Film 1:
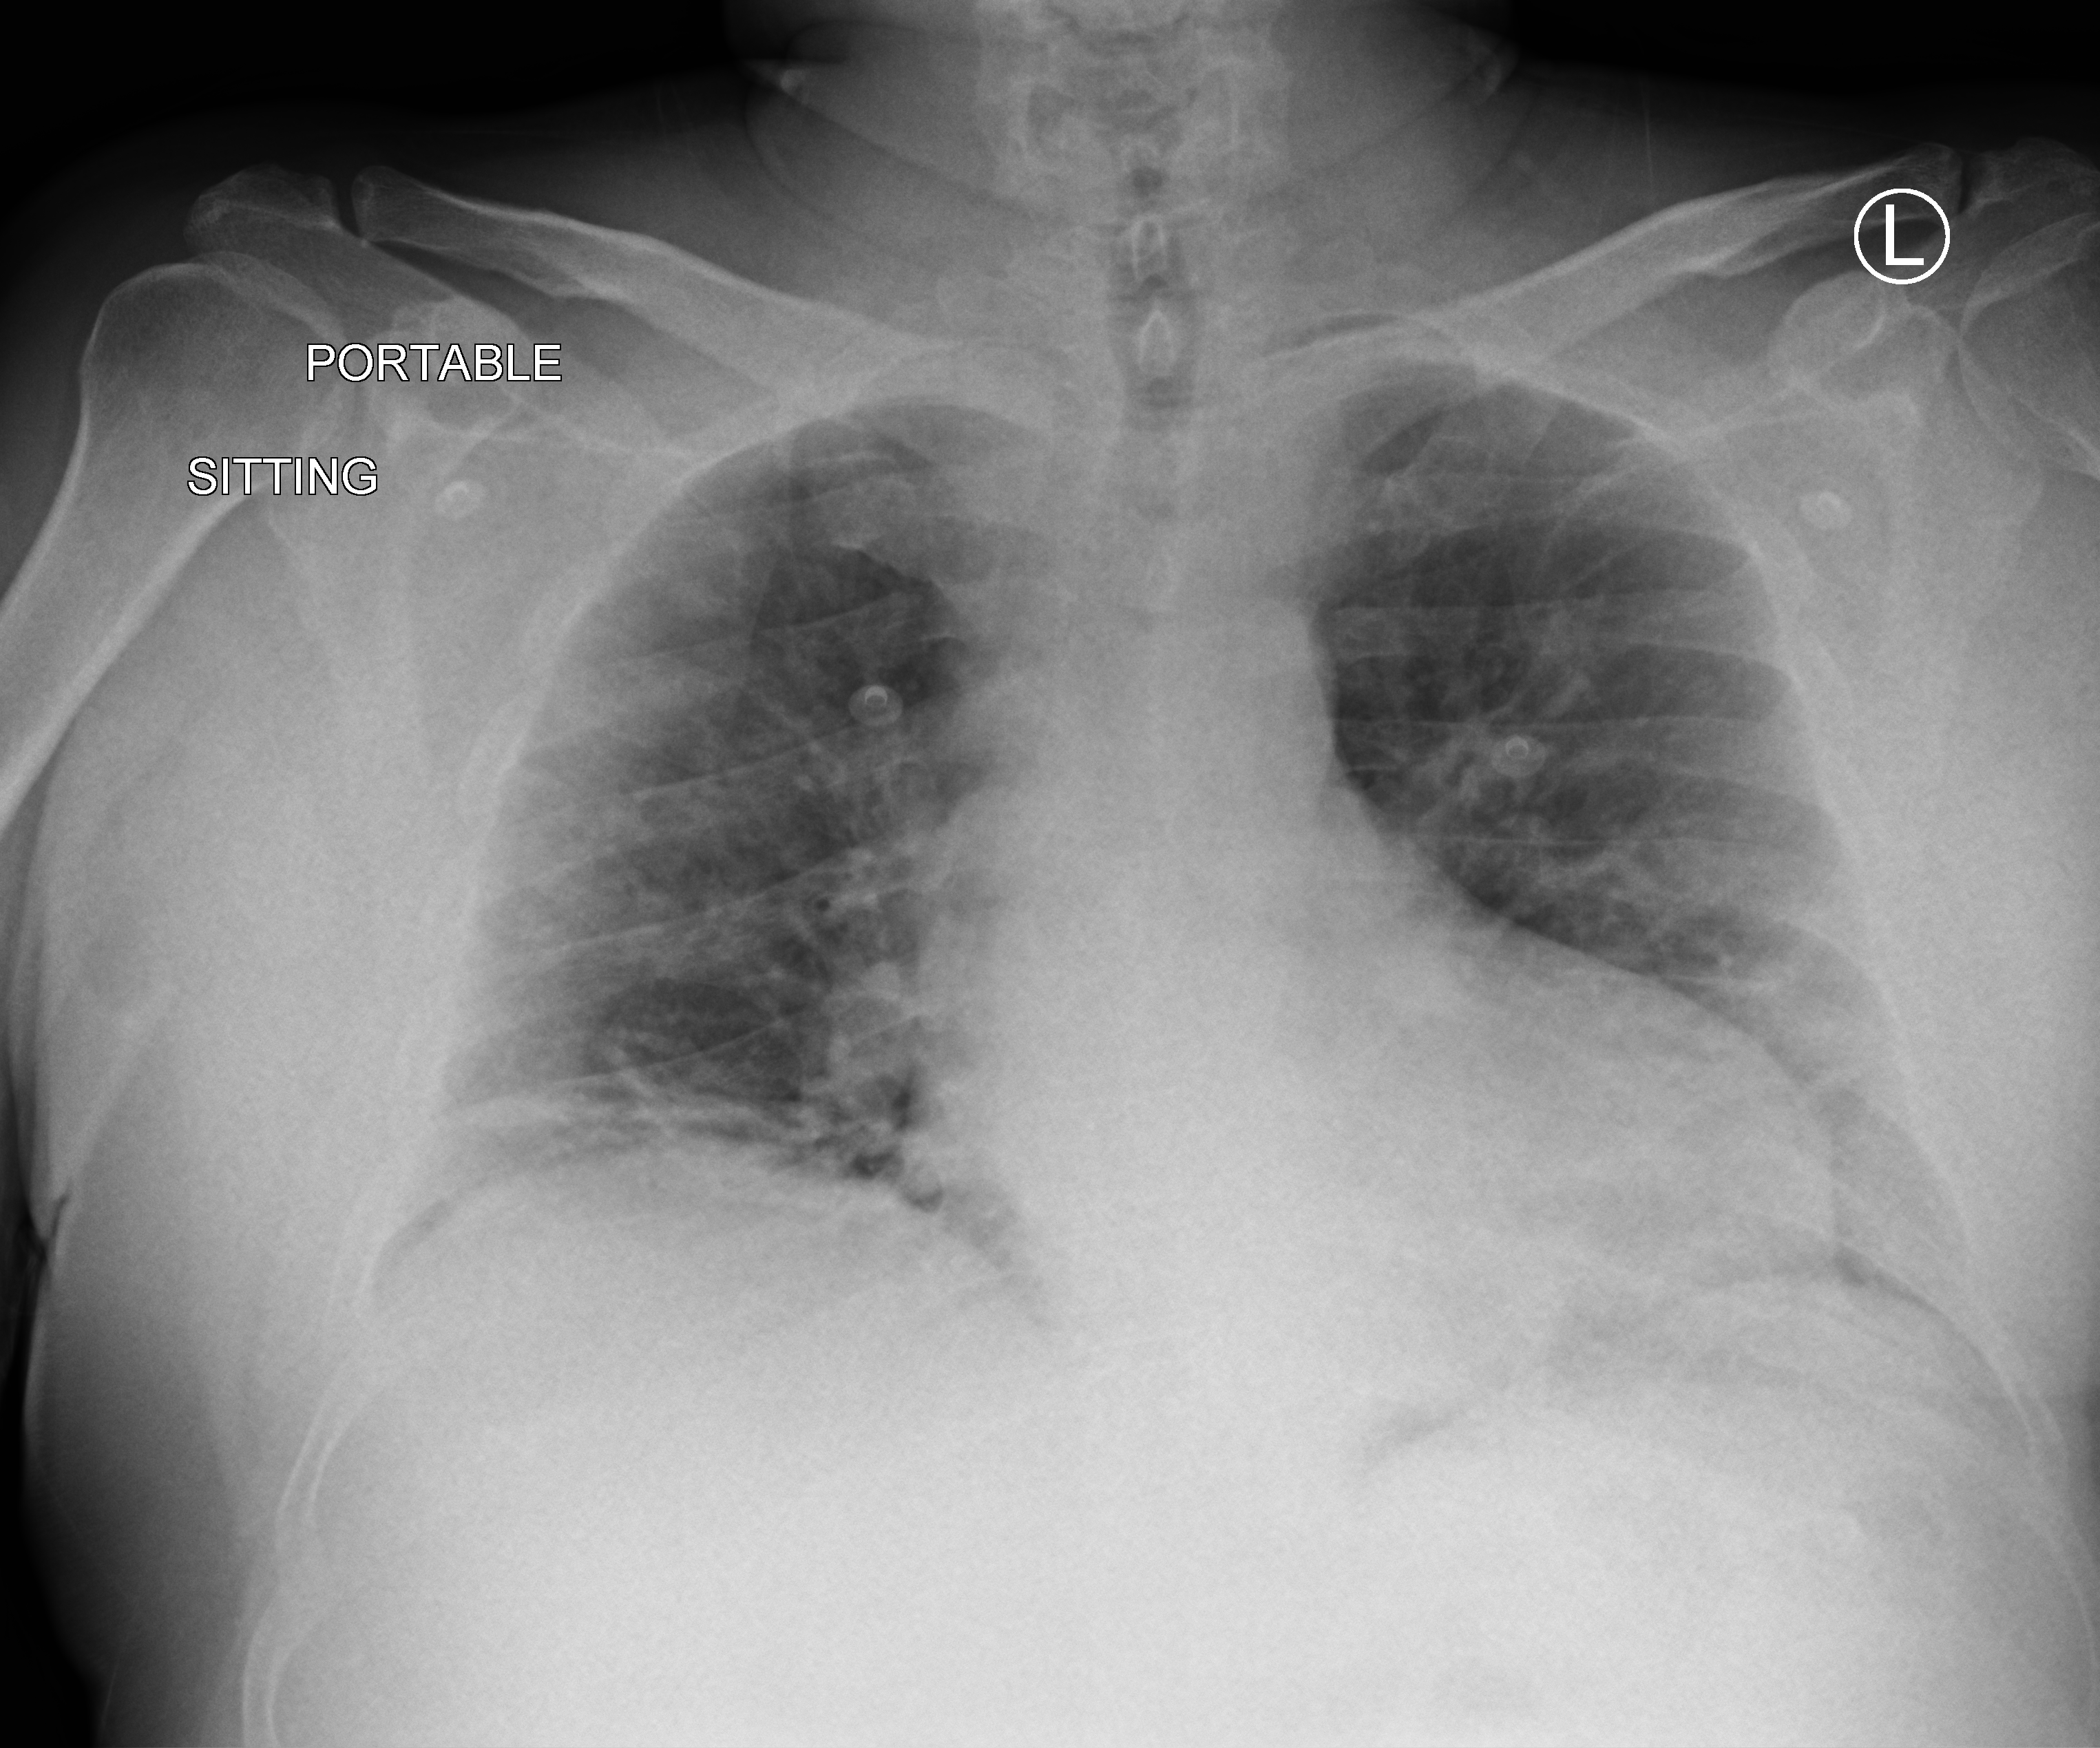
Frontal chest film.
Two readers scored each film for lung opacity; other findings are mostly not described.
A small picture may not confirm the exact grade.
Right lung: ground-glass opacity, involving 25–50%. Left lung: ground-glass opacity, involving 25–50%.
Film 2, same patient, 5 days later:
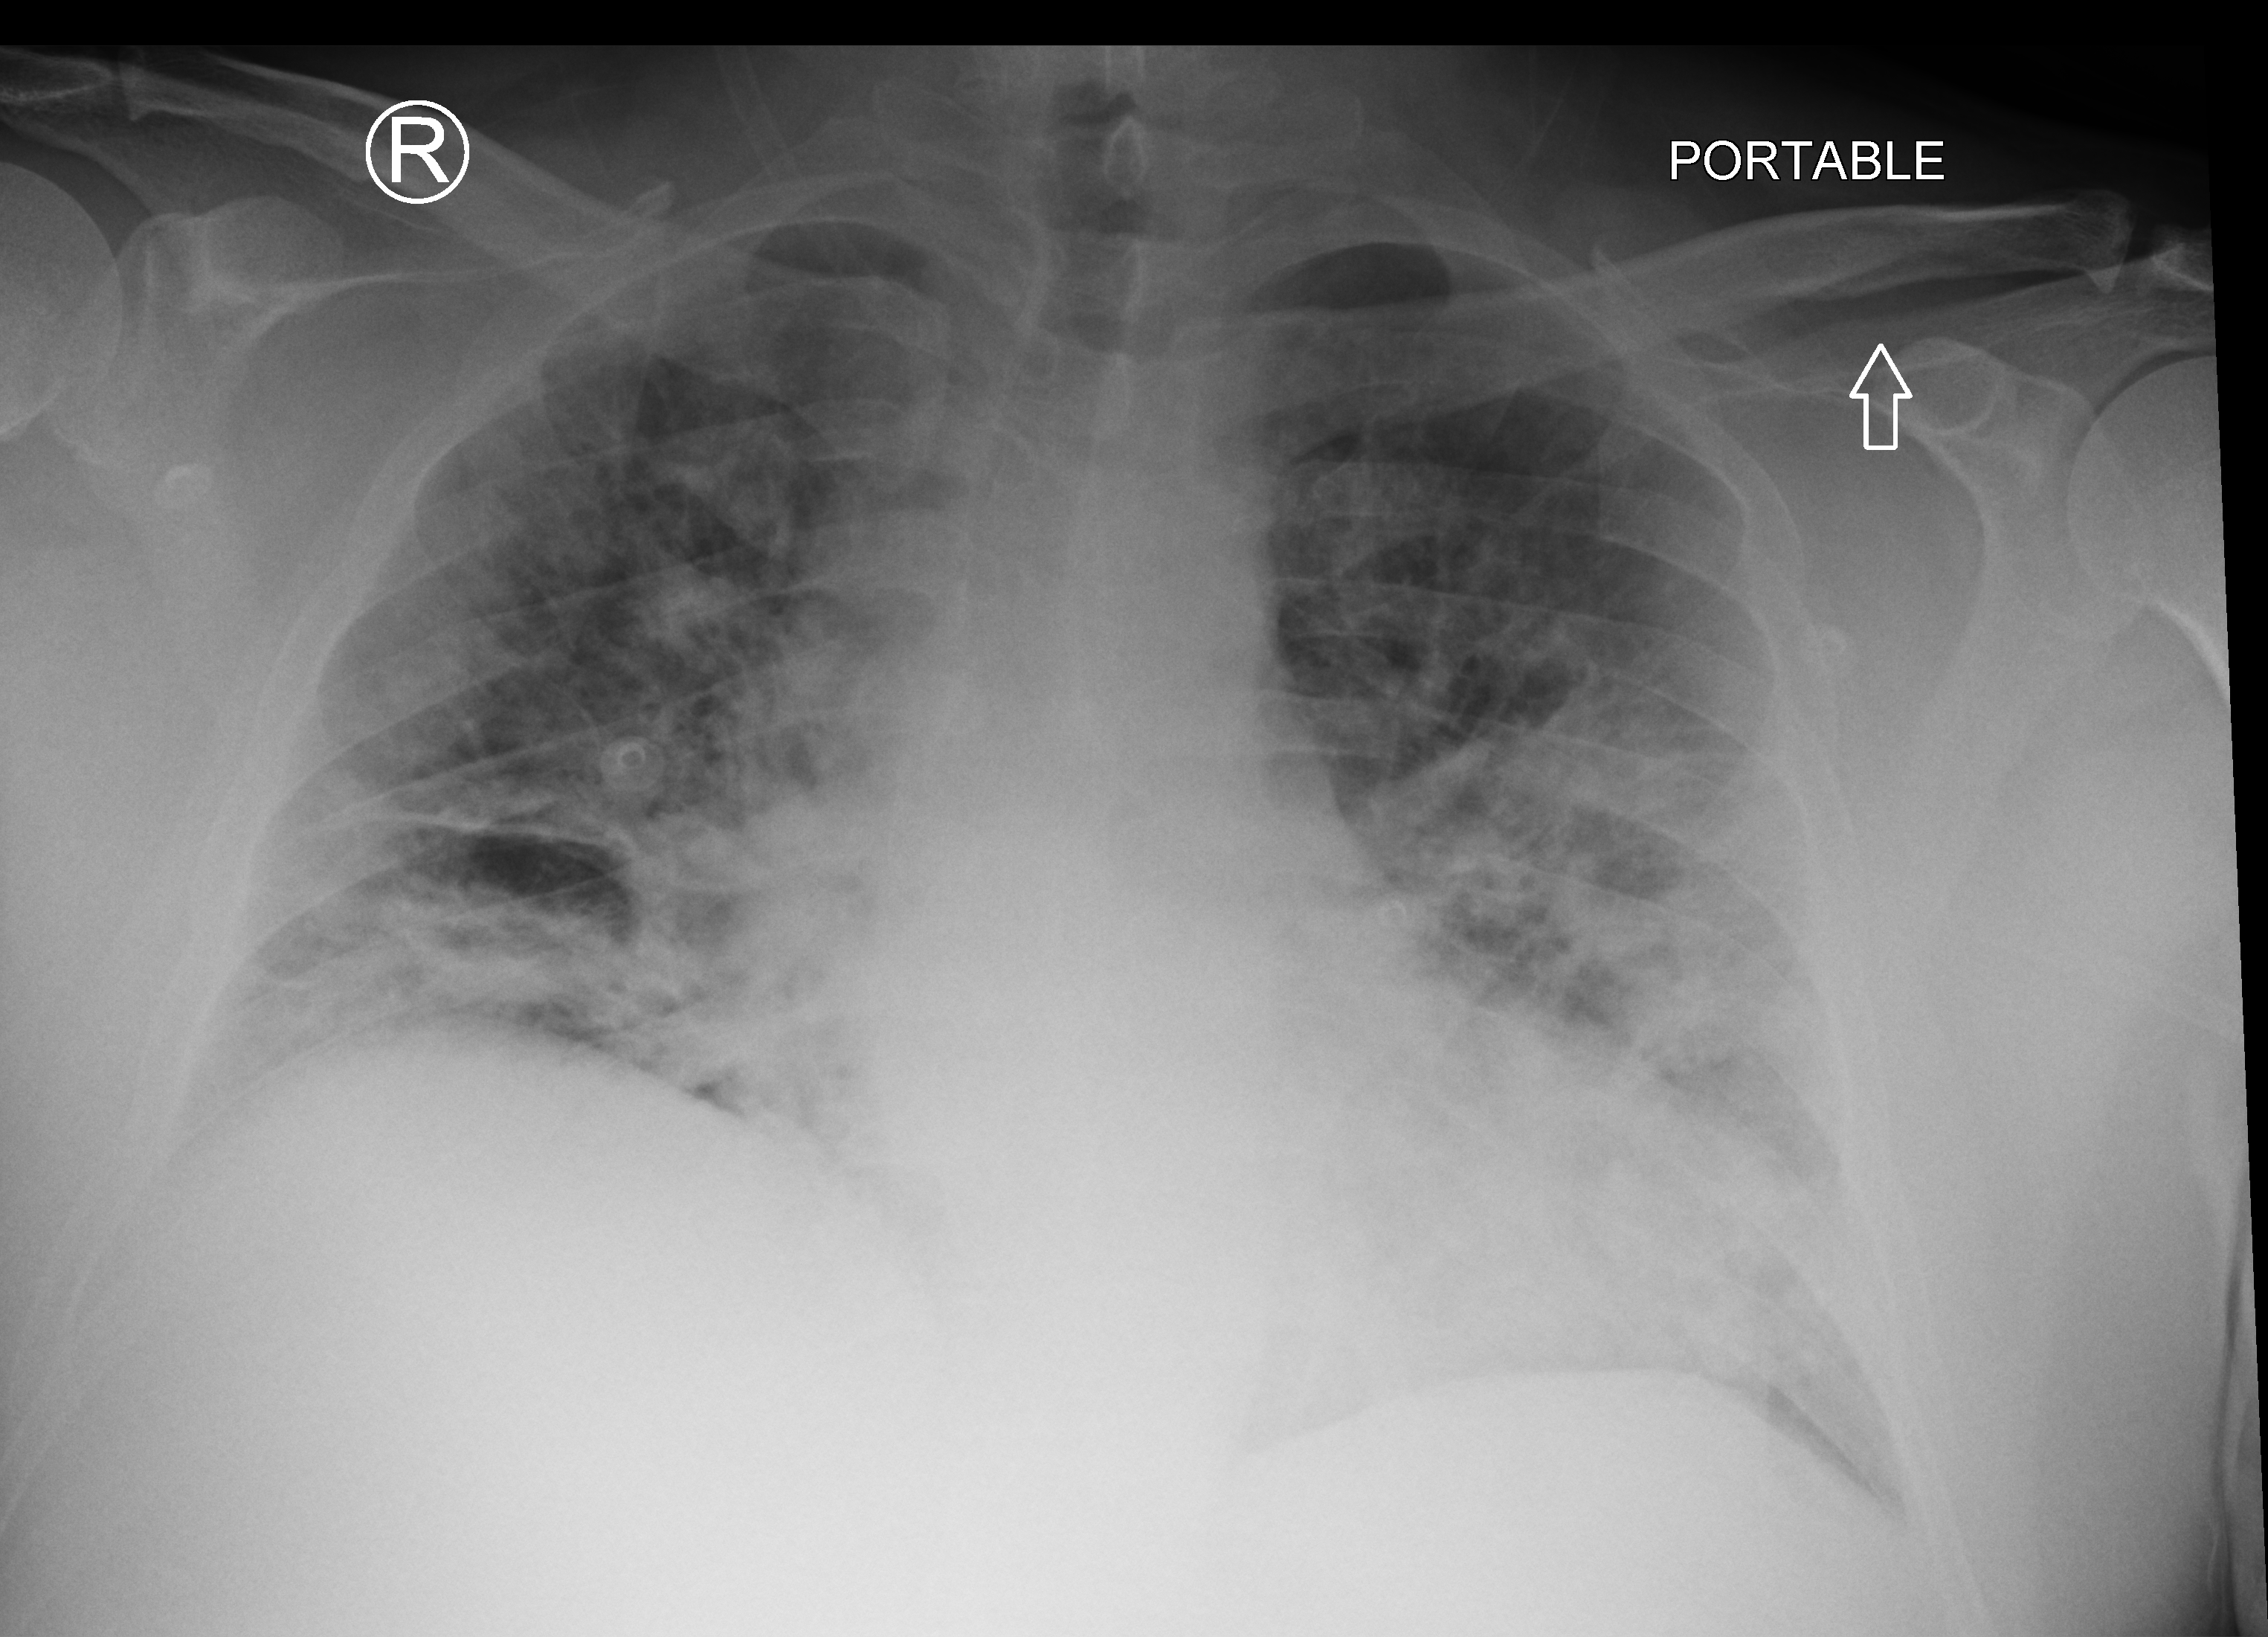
Right lung: mixed opacity, mostly ground-glass, involving 51–75%. Left lung: mixed opacity, mostly ground-glass, involving 25–75% (readers differ).
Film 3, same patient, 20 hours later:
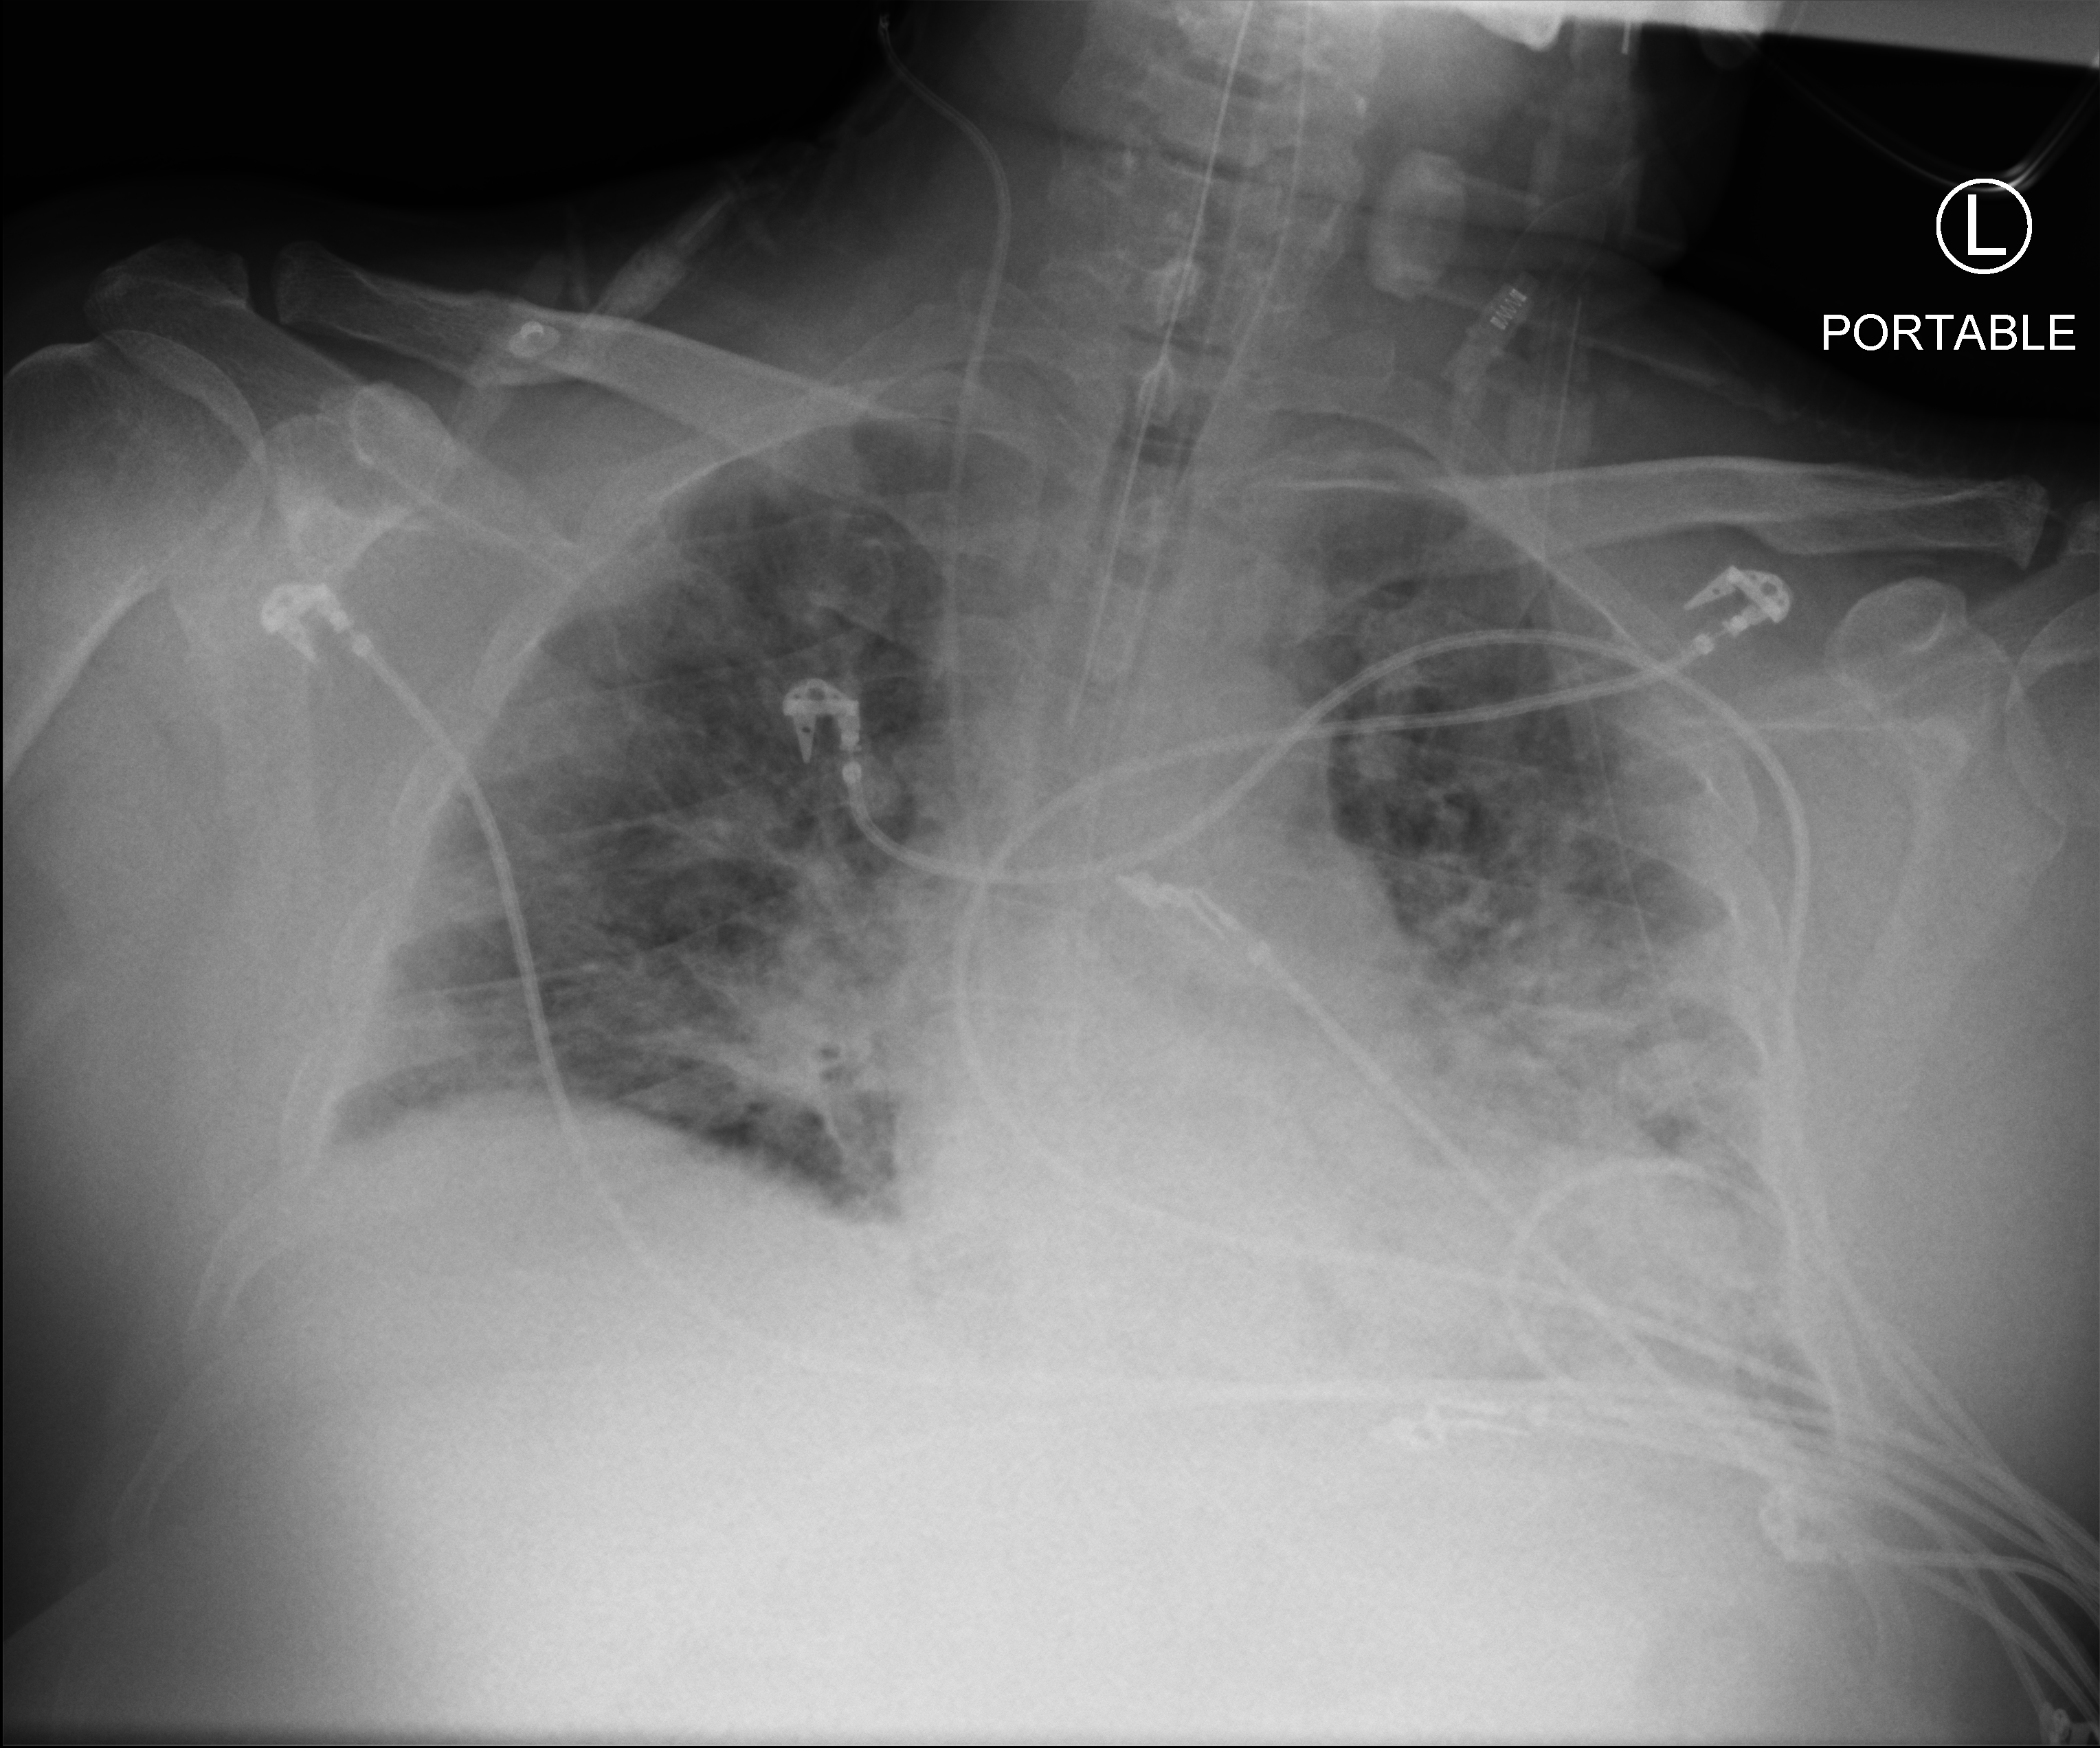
Right lung: ground-glass opacity, involving up to 50% (readers differ). Left lung: mixed opacity, mostly consolidation, involving 25–75% (readers differ).
The first and last films have the same mean total extent, 4 of 8.